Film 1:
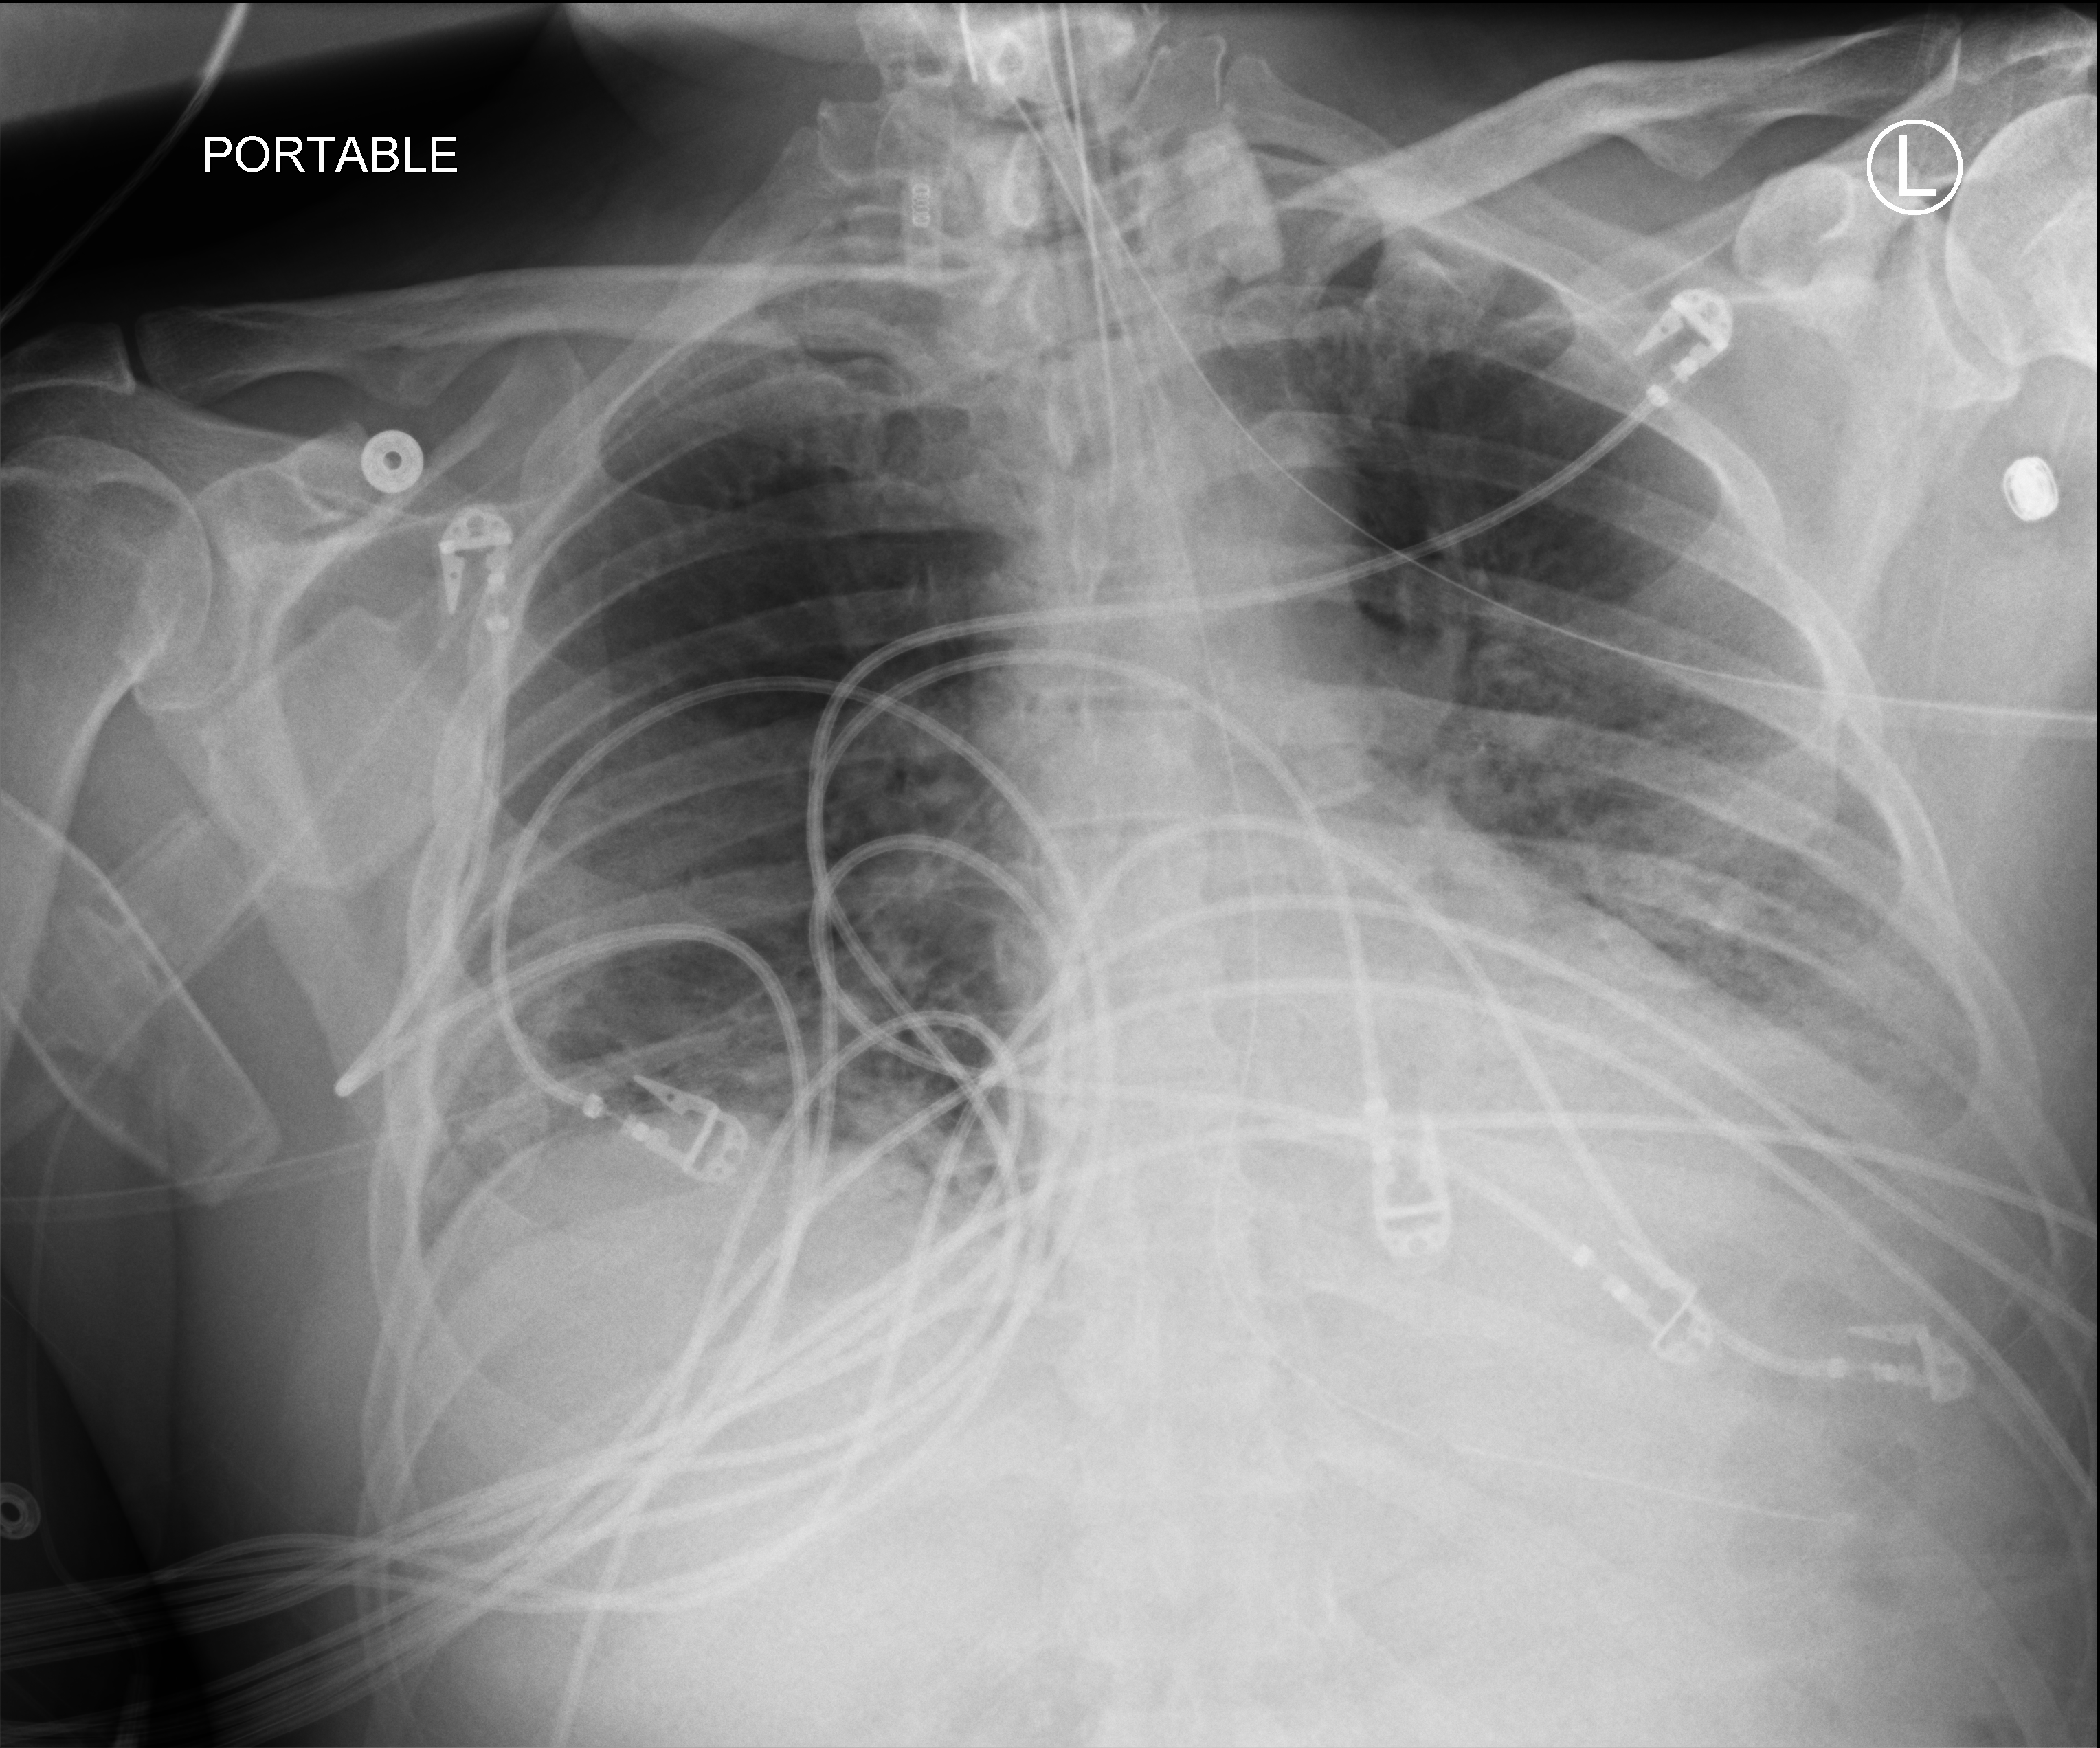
Frontal chest film.
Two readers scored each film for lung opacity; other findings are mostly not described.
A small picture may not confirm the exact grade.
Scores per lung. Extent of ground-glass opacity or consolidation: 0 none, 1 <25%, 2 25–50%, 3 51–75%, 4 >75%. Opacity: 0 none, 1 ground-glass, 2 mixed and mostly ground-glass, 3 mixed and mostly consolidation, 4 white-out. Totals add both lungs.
{"reads": [{"right_extent": 2, "right_opacity": 1, "left_extent": 2, "left_opacity": 1}, {"right_extent": 1, "right_opacity": 1, "left_extent": 2, "left_opacity": 1}]}
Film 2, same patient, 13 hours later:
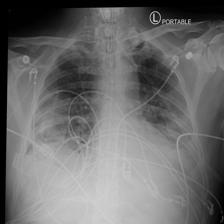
{"reads": [{"right_extent": 2, "right_opacity": 1, "left_extent": 2, "left_opacity": 1}, {"right_extent": 2, "right_opacity": 1, "left_extent": 2, "left_opacity": 1}]}
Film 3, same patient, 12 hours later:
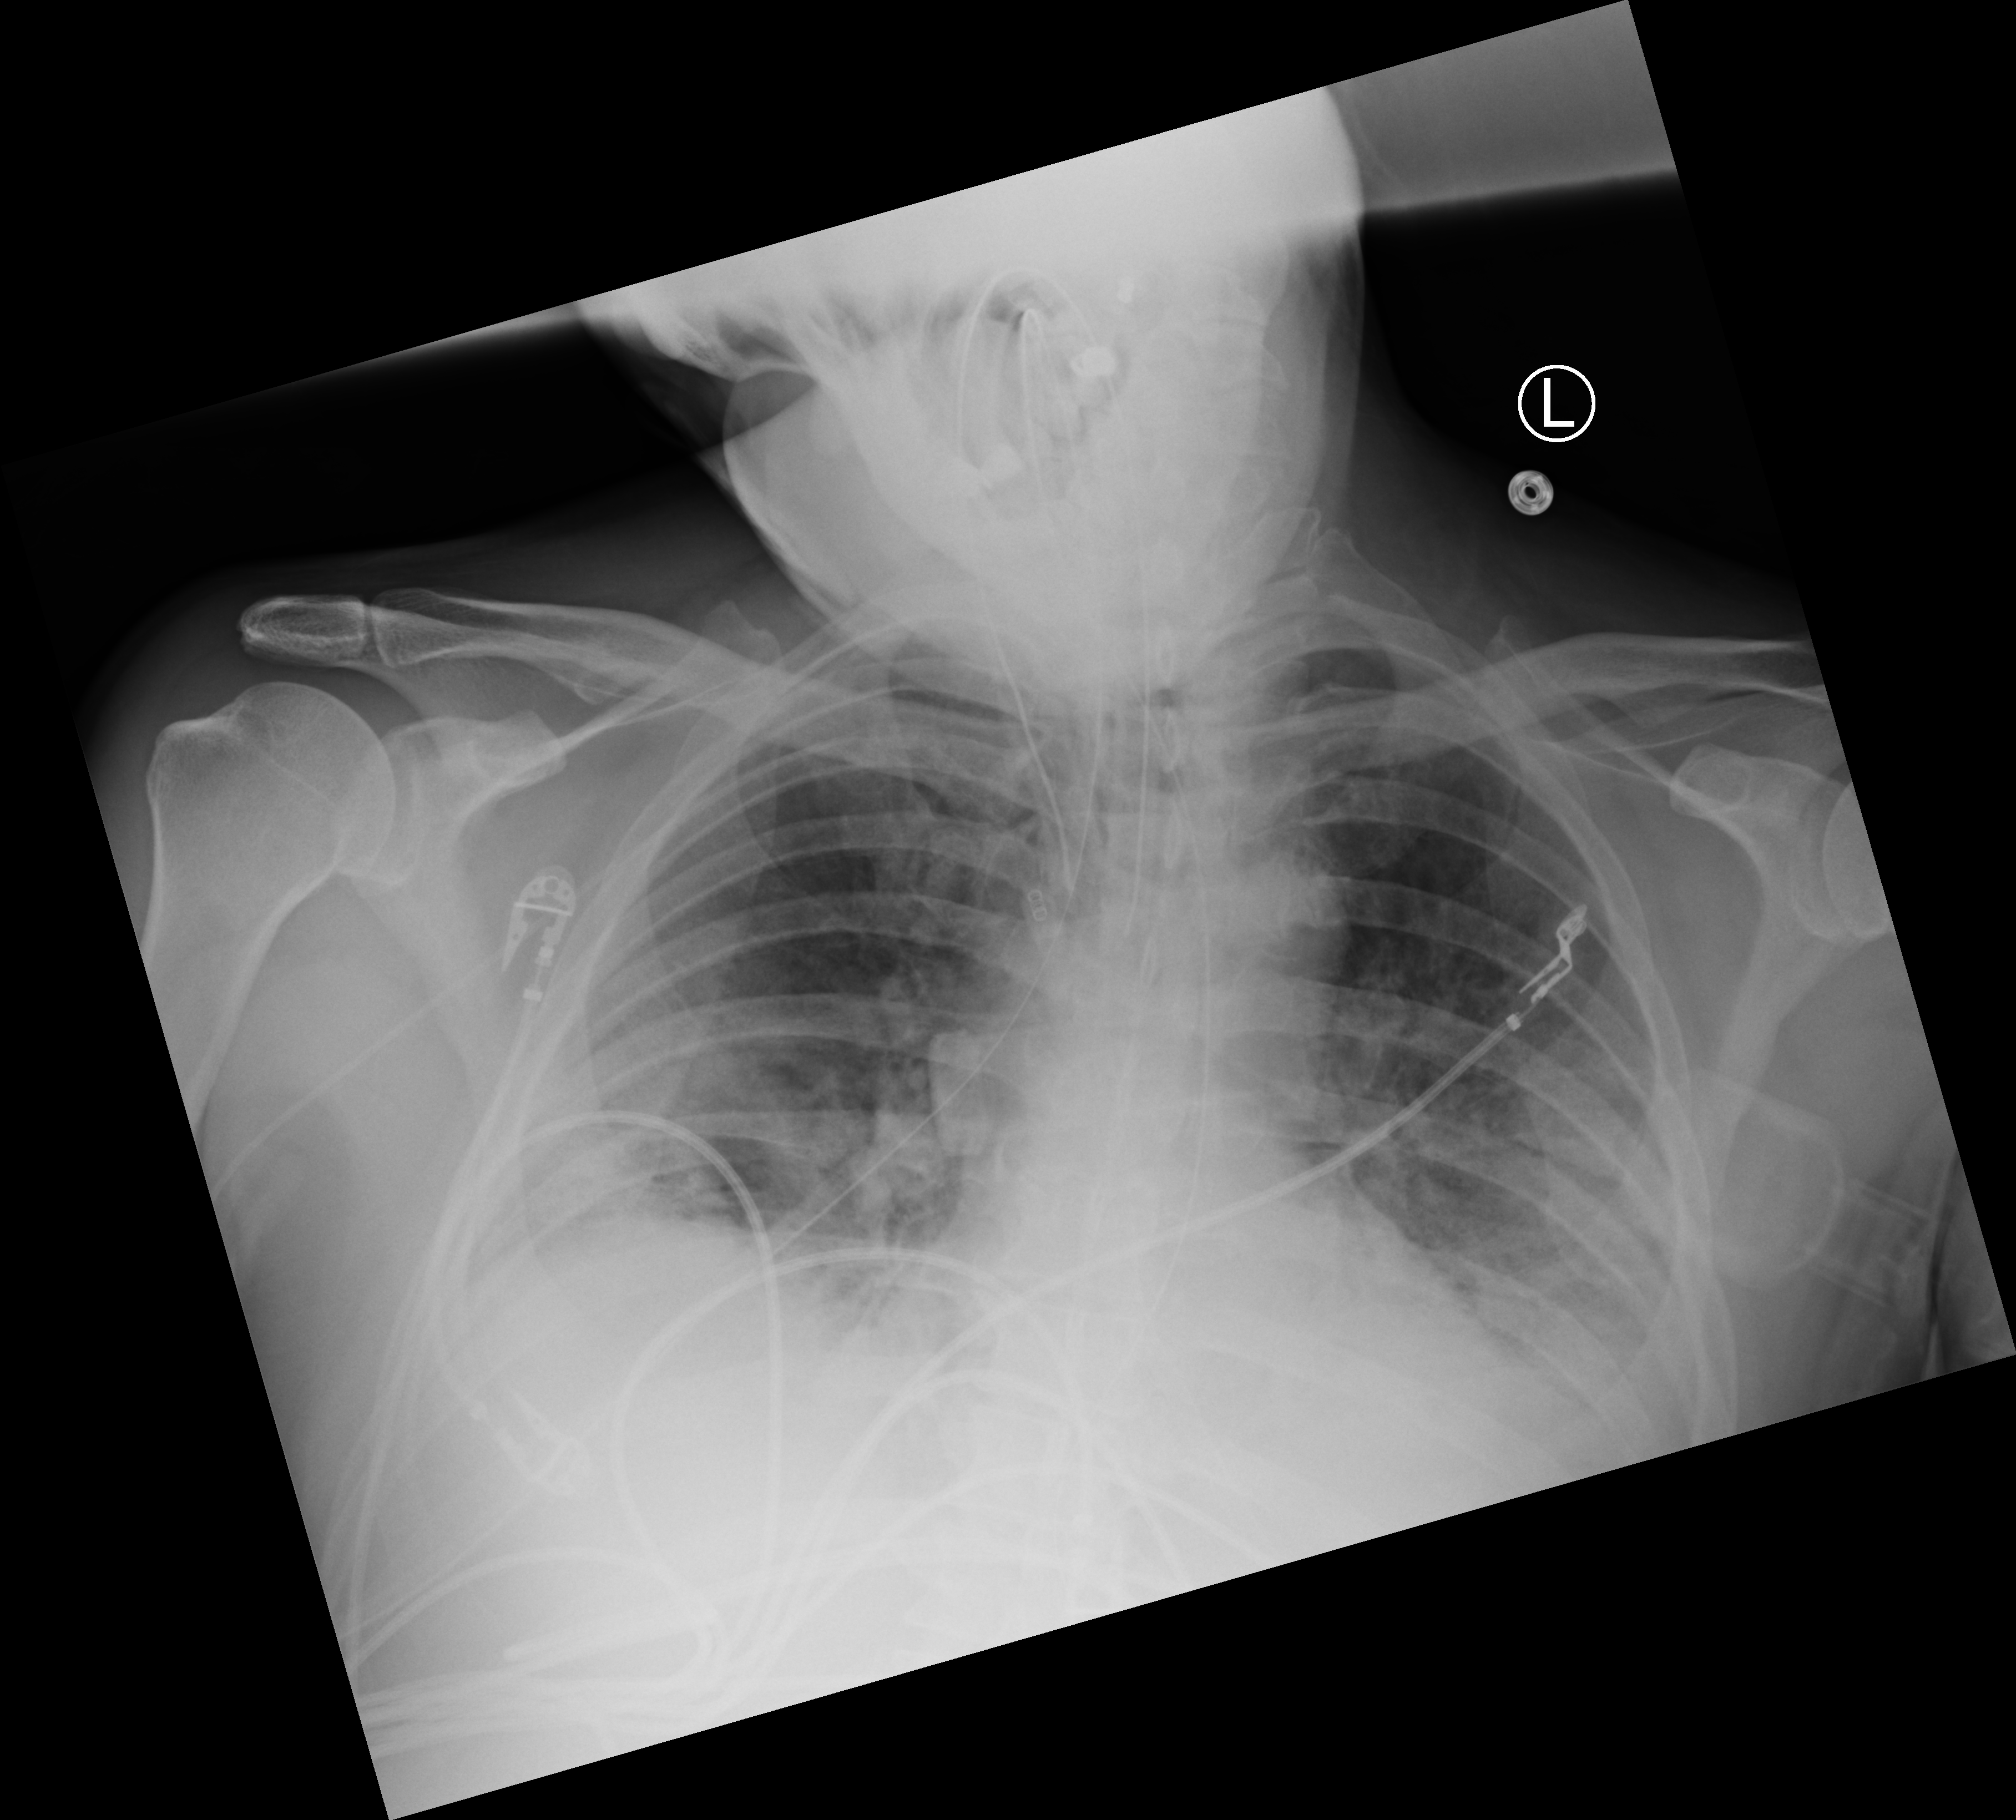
{"reads": [{"right_extent": 2, "right_opacity": 1, "left_extent": 2, "left_opacity": 1}, {"right_extent": 2, "right_opacity": 2, "left_extent": 2, "left_opacity": 2}]}
From the first film to the last, mean total extent rose from 3.5 to 4 of 8.